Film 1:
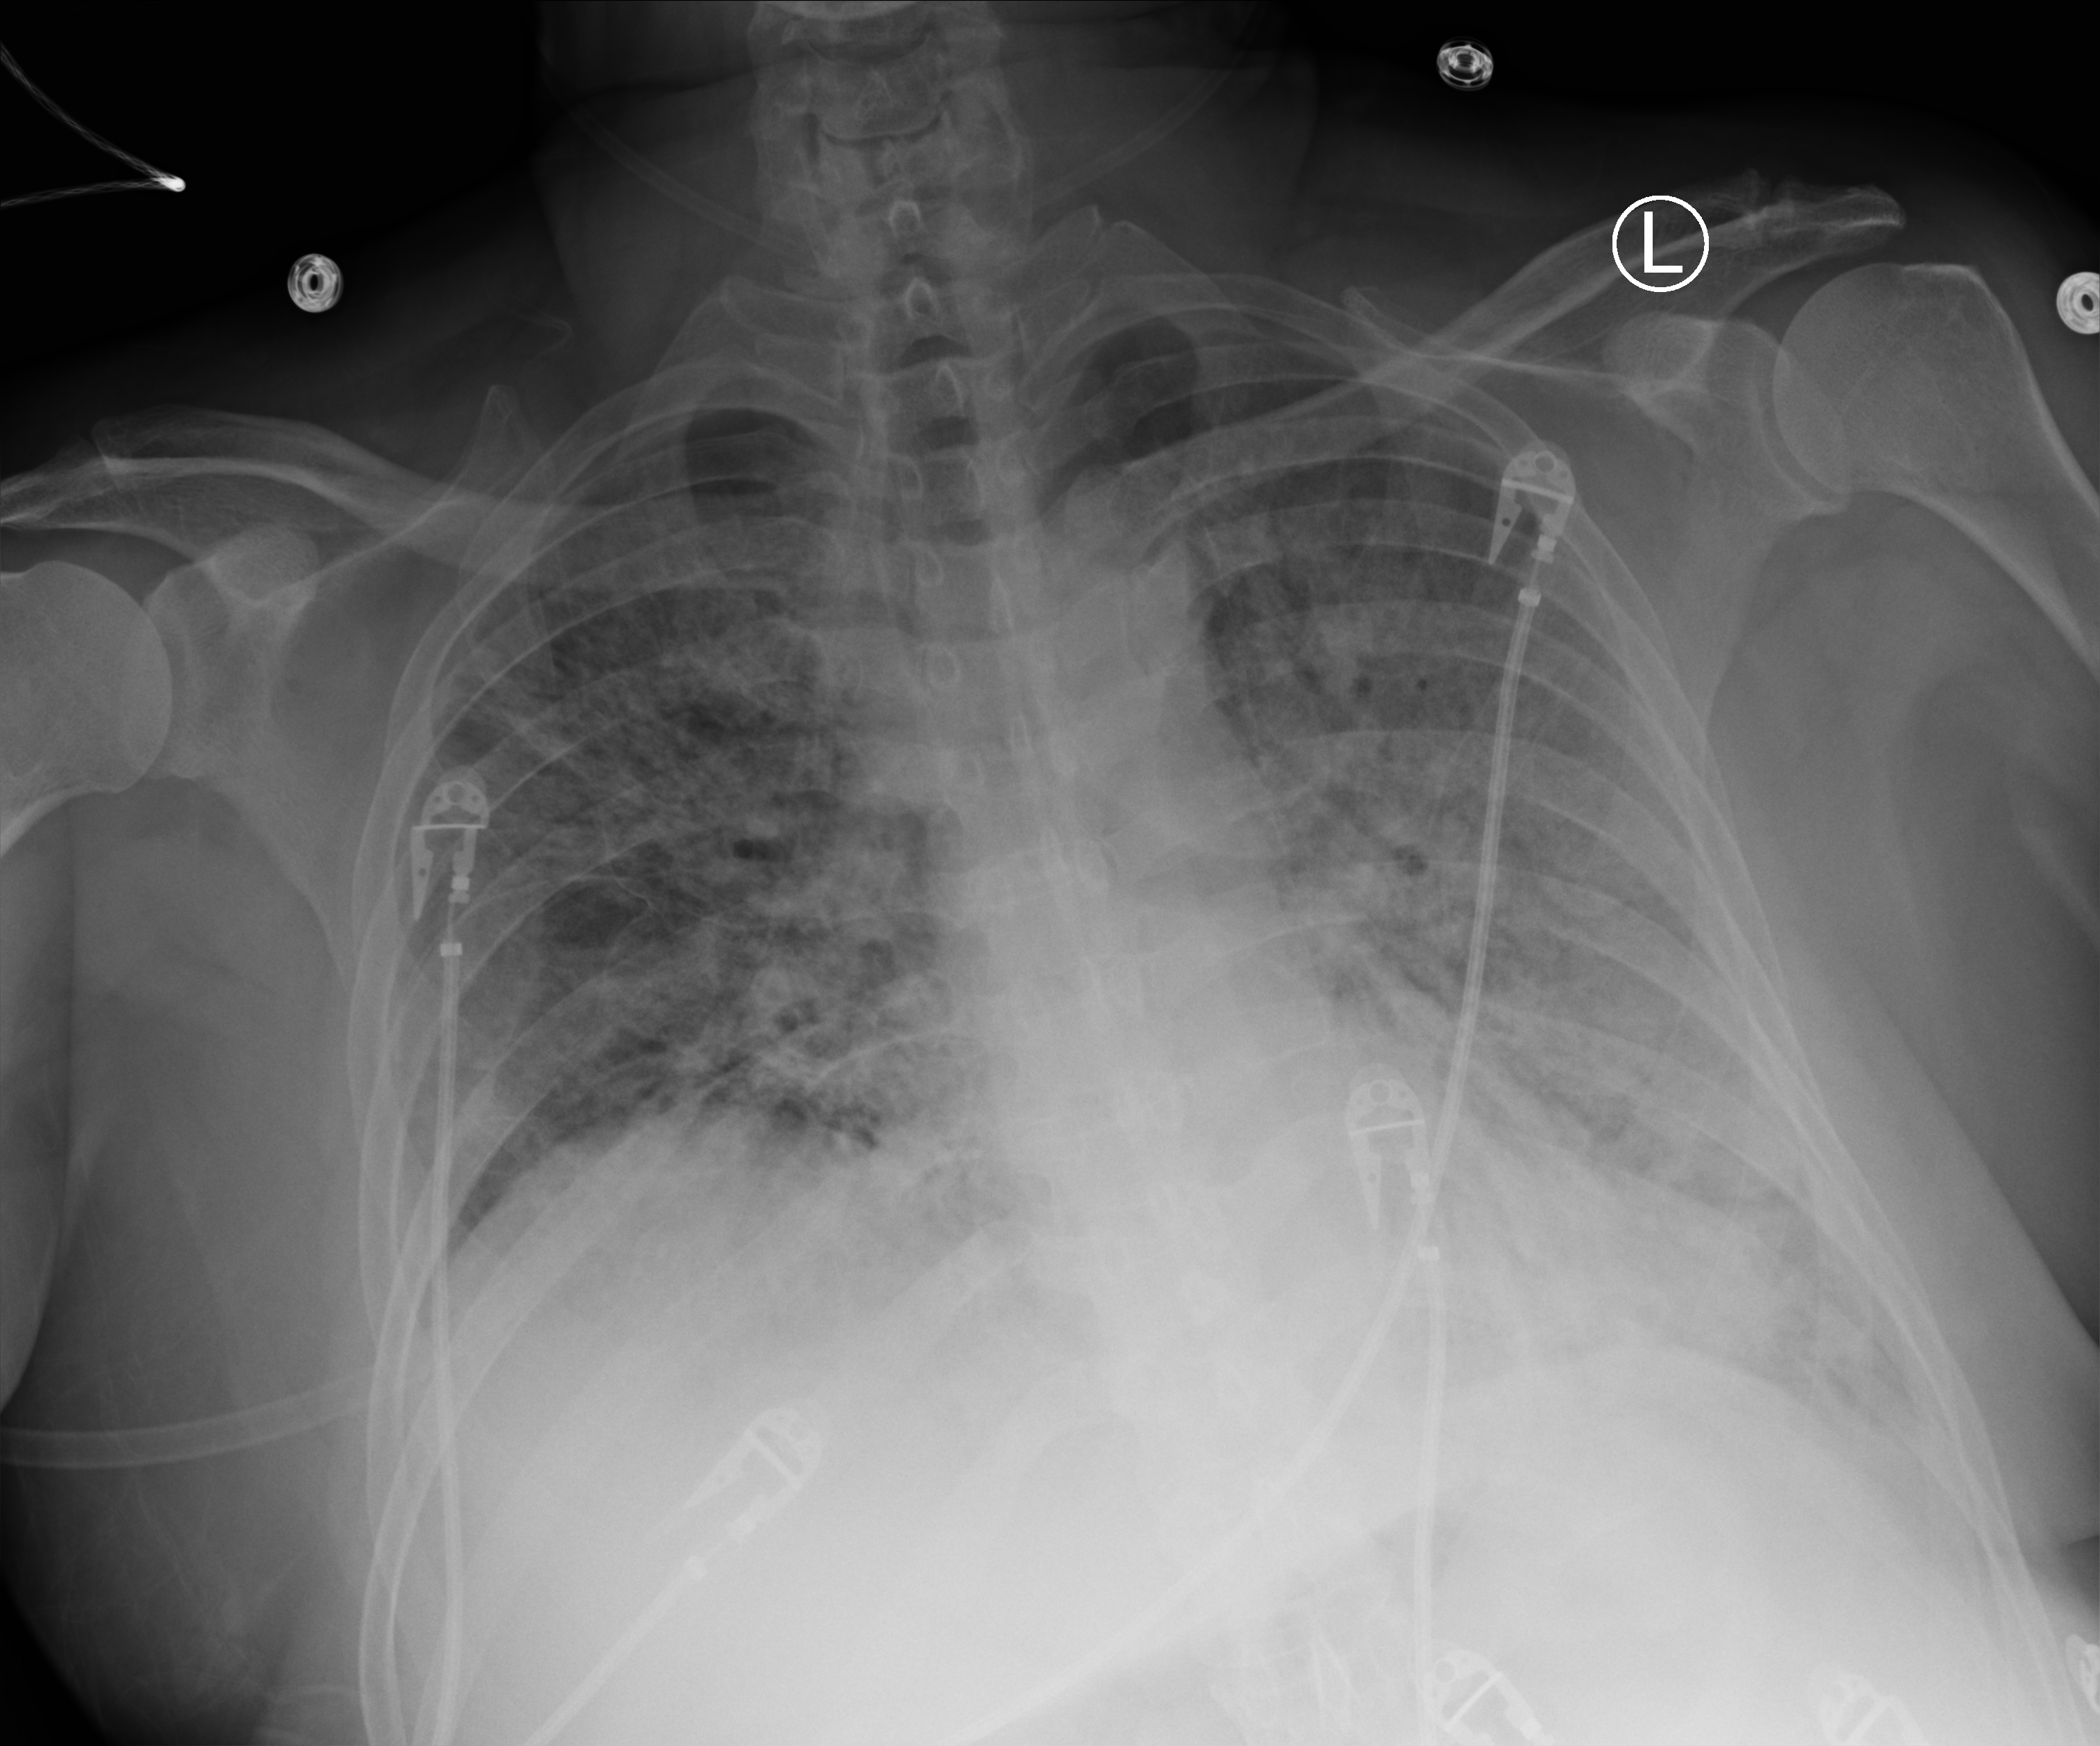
Frontal chest radiograph.
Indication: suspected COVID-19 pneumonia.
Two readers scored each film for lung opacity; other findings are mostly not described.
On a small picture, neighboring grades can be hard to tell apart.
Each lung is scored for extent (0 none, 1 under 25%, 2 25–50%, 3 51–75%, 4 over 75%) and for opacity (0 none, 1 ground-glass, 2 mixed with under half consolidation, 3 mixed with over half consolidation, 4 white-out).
{"reads": [{"right_extent": 4, "right_opacity": 3, "left_extent": 4, "left_opacity": 3}, {"right_extent": 4, "right_opacity": 3, "left_extent": 4, "left_opacity": 3}]}
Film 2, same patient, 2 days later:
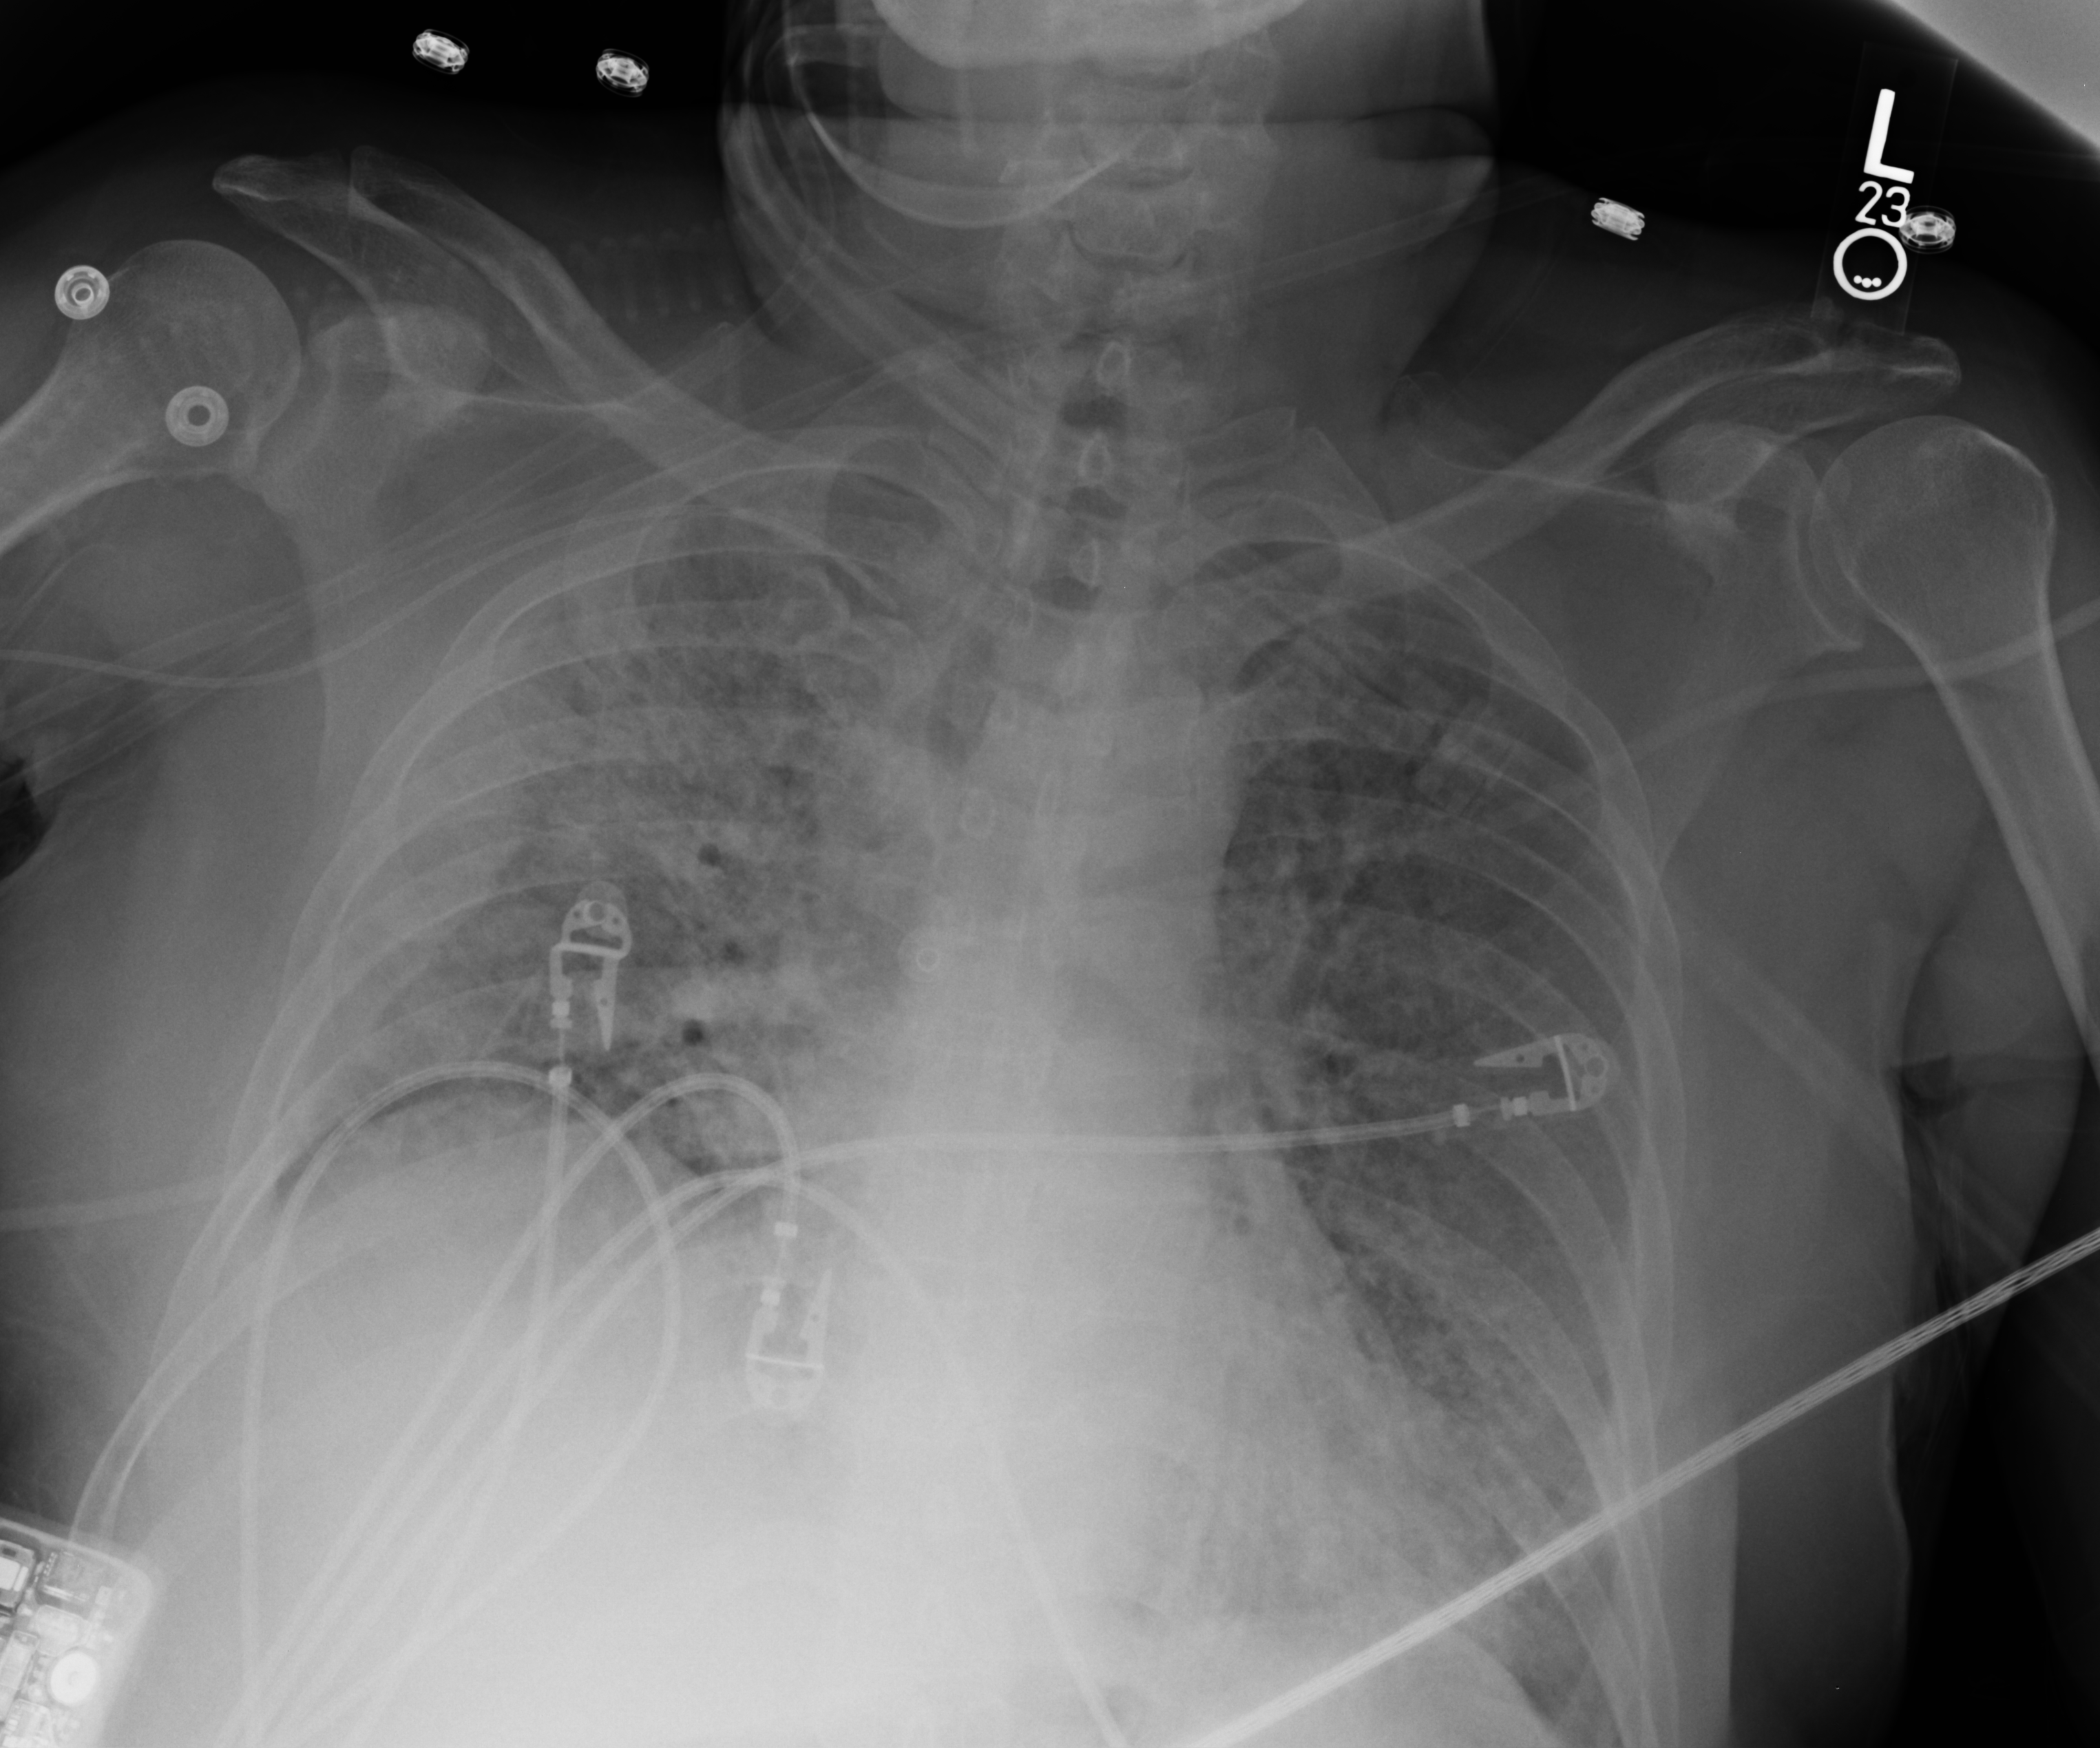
{"reads": [{"right_extent": 4, "right_opacity": 4, "left_extent": 4, "left_opacity": 3}, {"right_extent": 4, "right_opacity": 3, "left_extent": 4, "left_opacity": 3}]}
Mean total extent is 8 of 8 on both the first and the last film.